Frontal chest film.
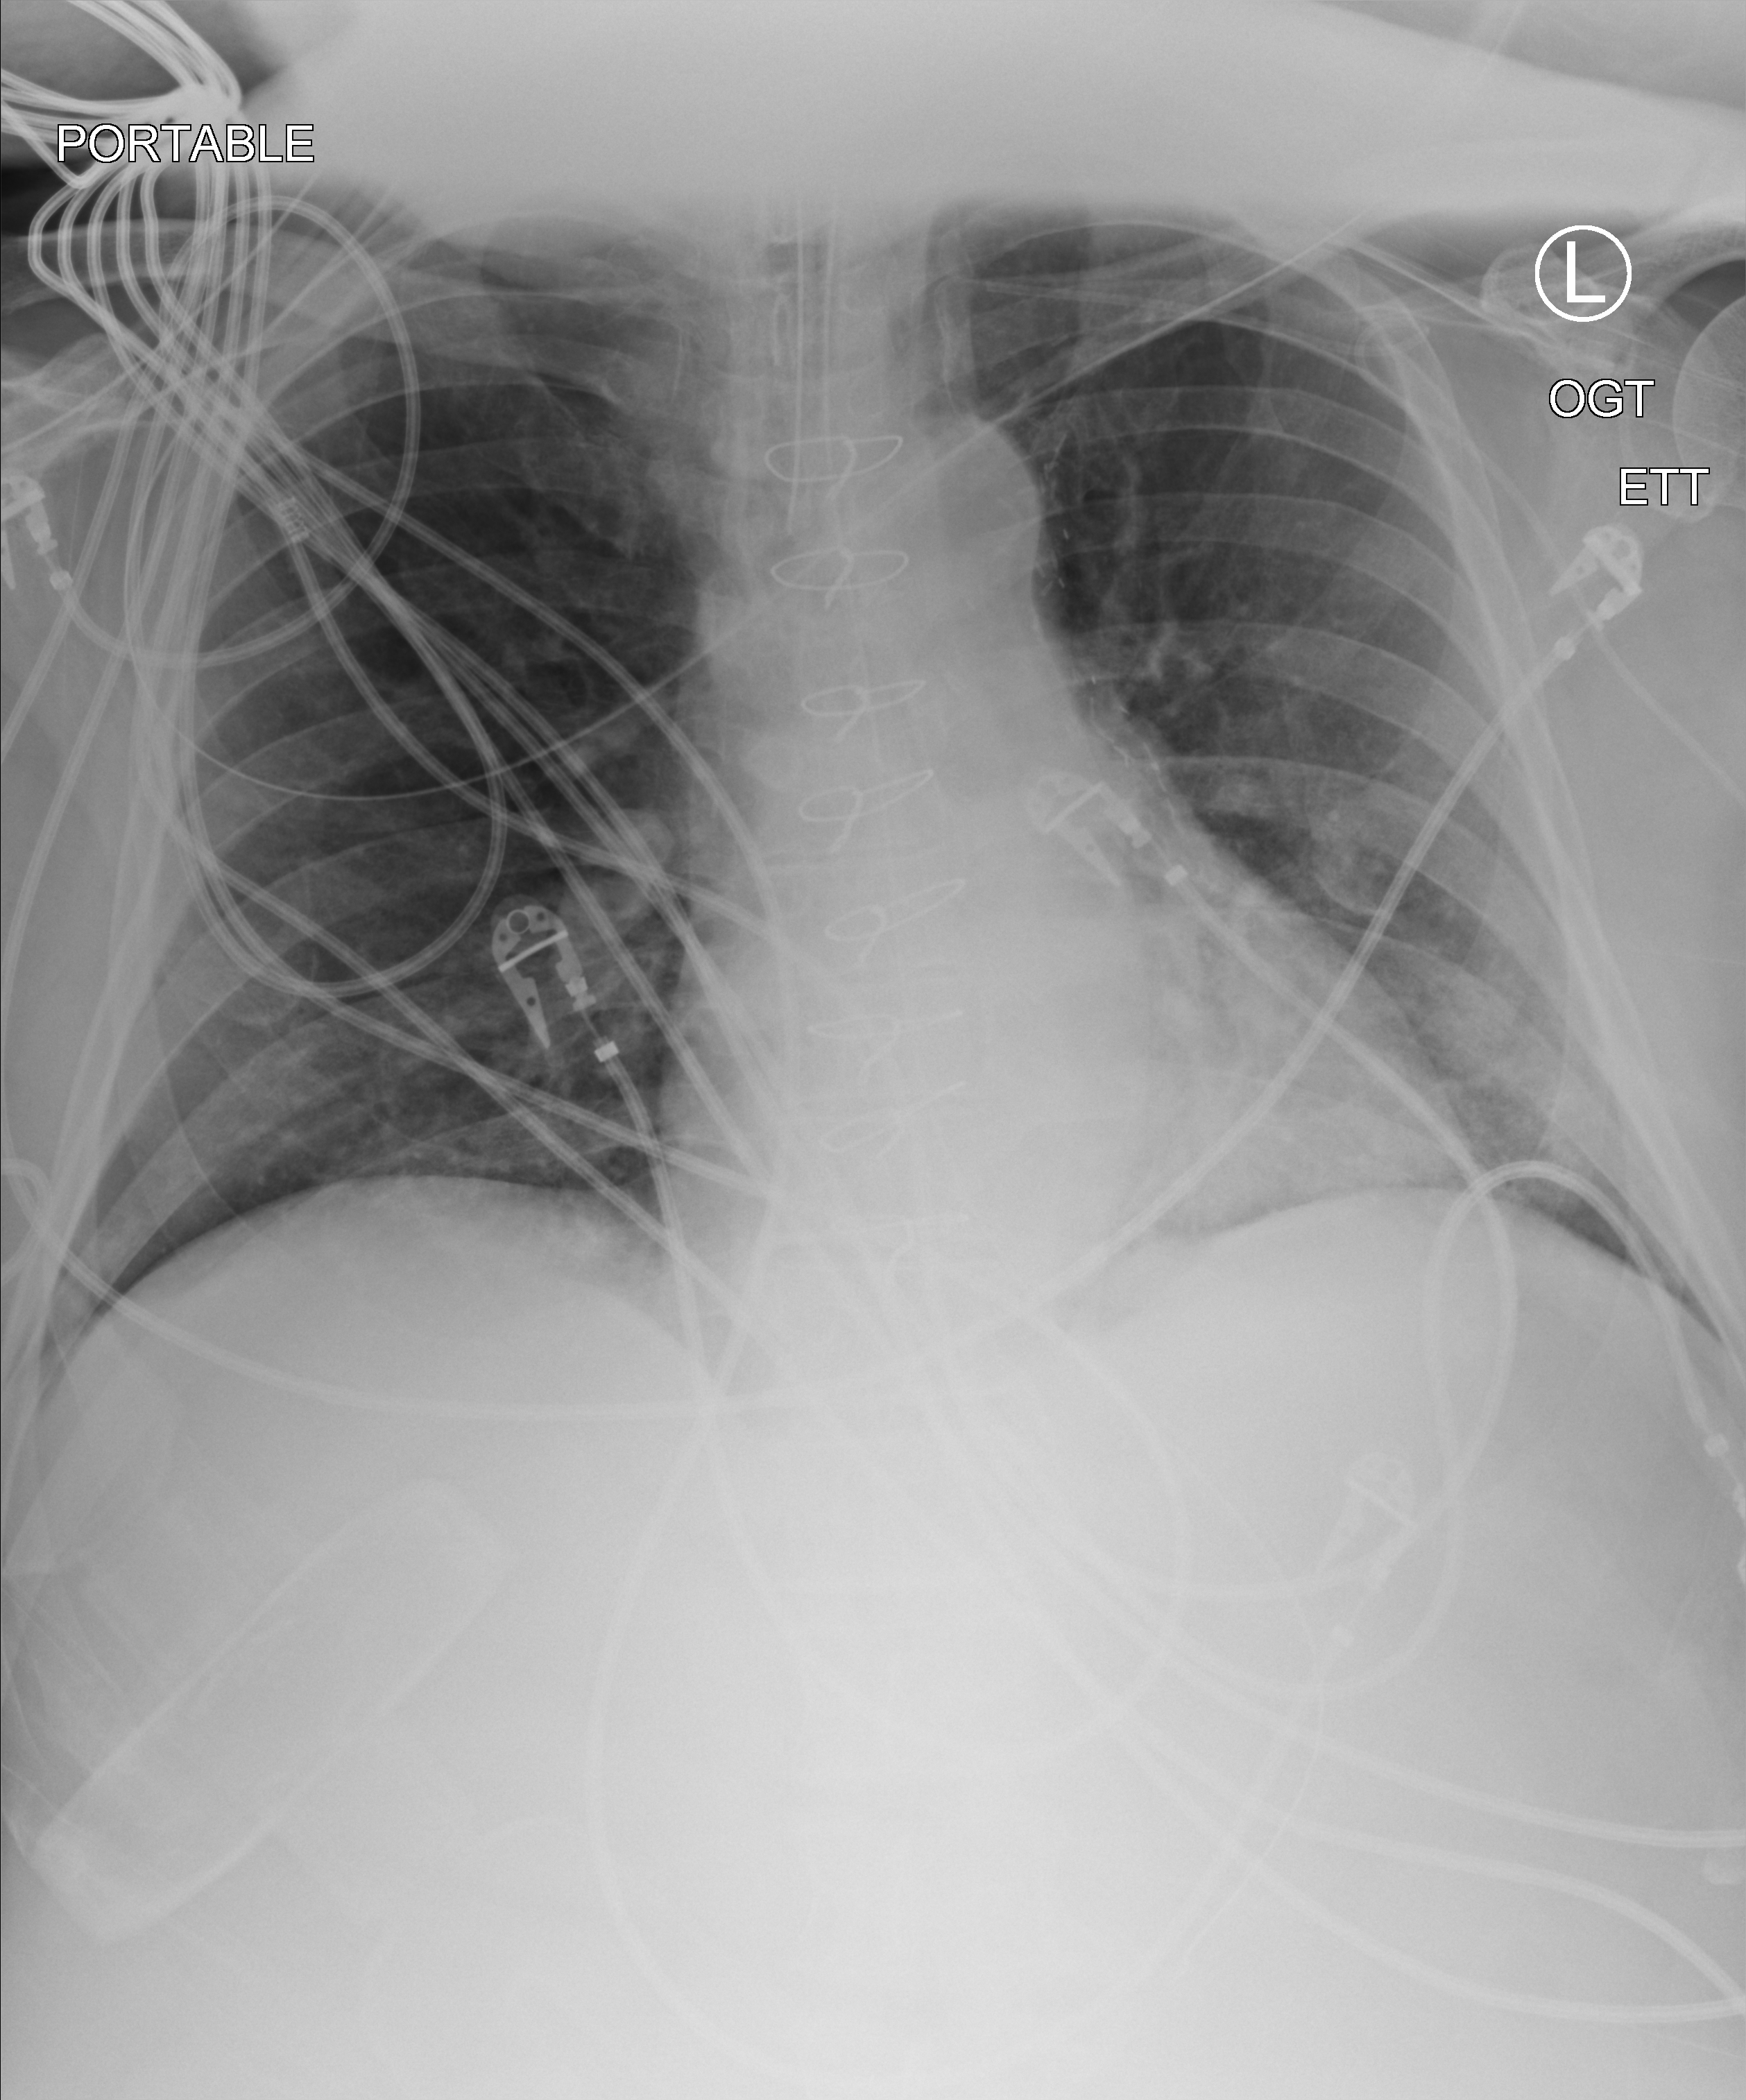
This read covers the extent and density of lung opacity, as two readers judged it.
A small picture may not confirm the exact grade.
Right lung: clear to one reader; ground-glass opacity involving under 25% to the other. Left lung: one reader saw ground-glass opacity, involving under 25%; the other saw mixed opacity, mostly ground-glass, involving under 25%.